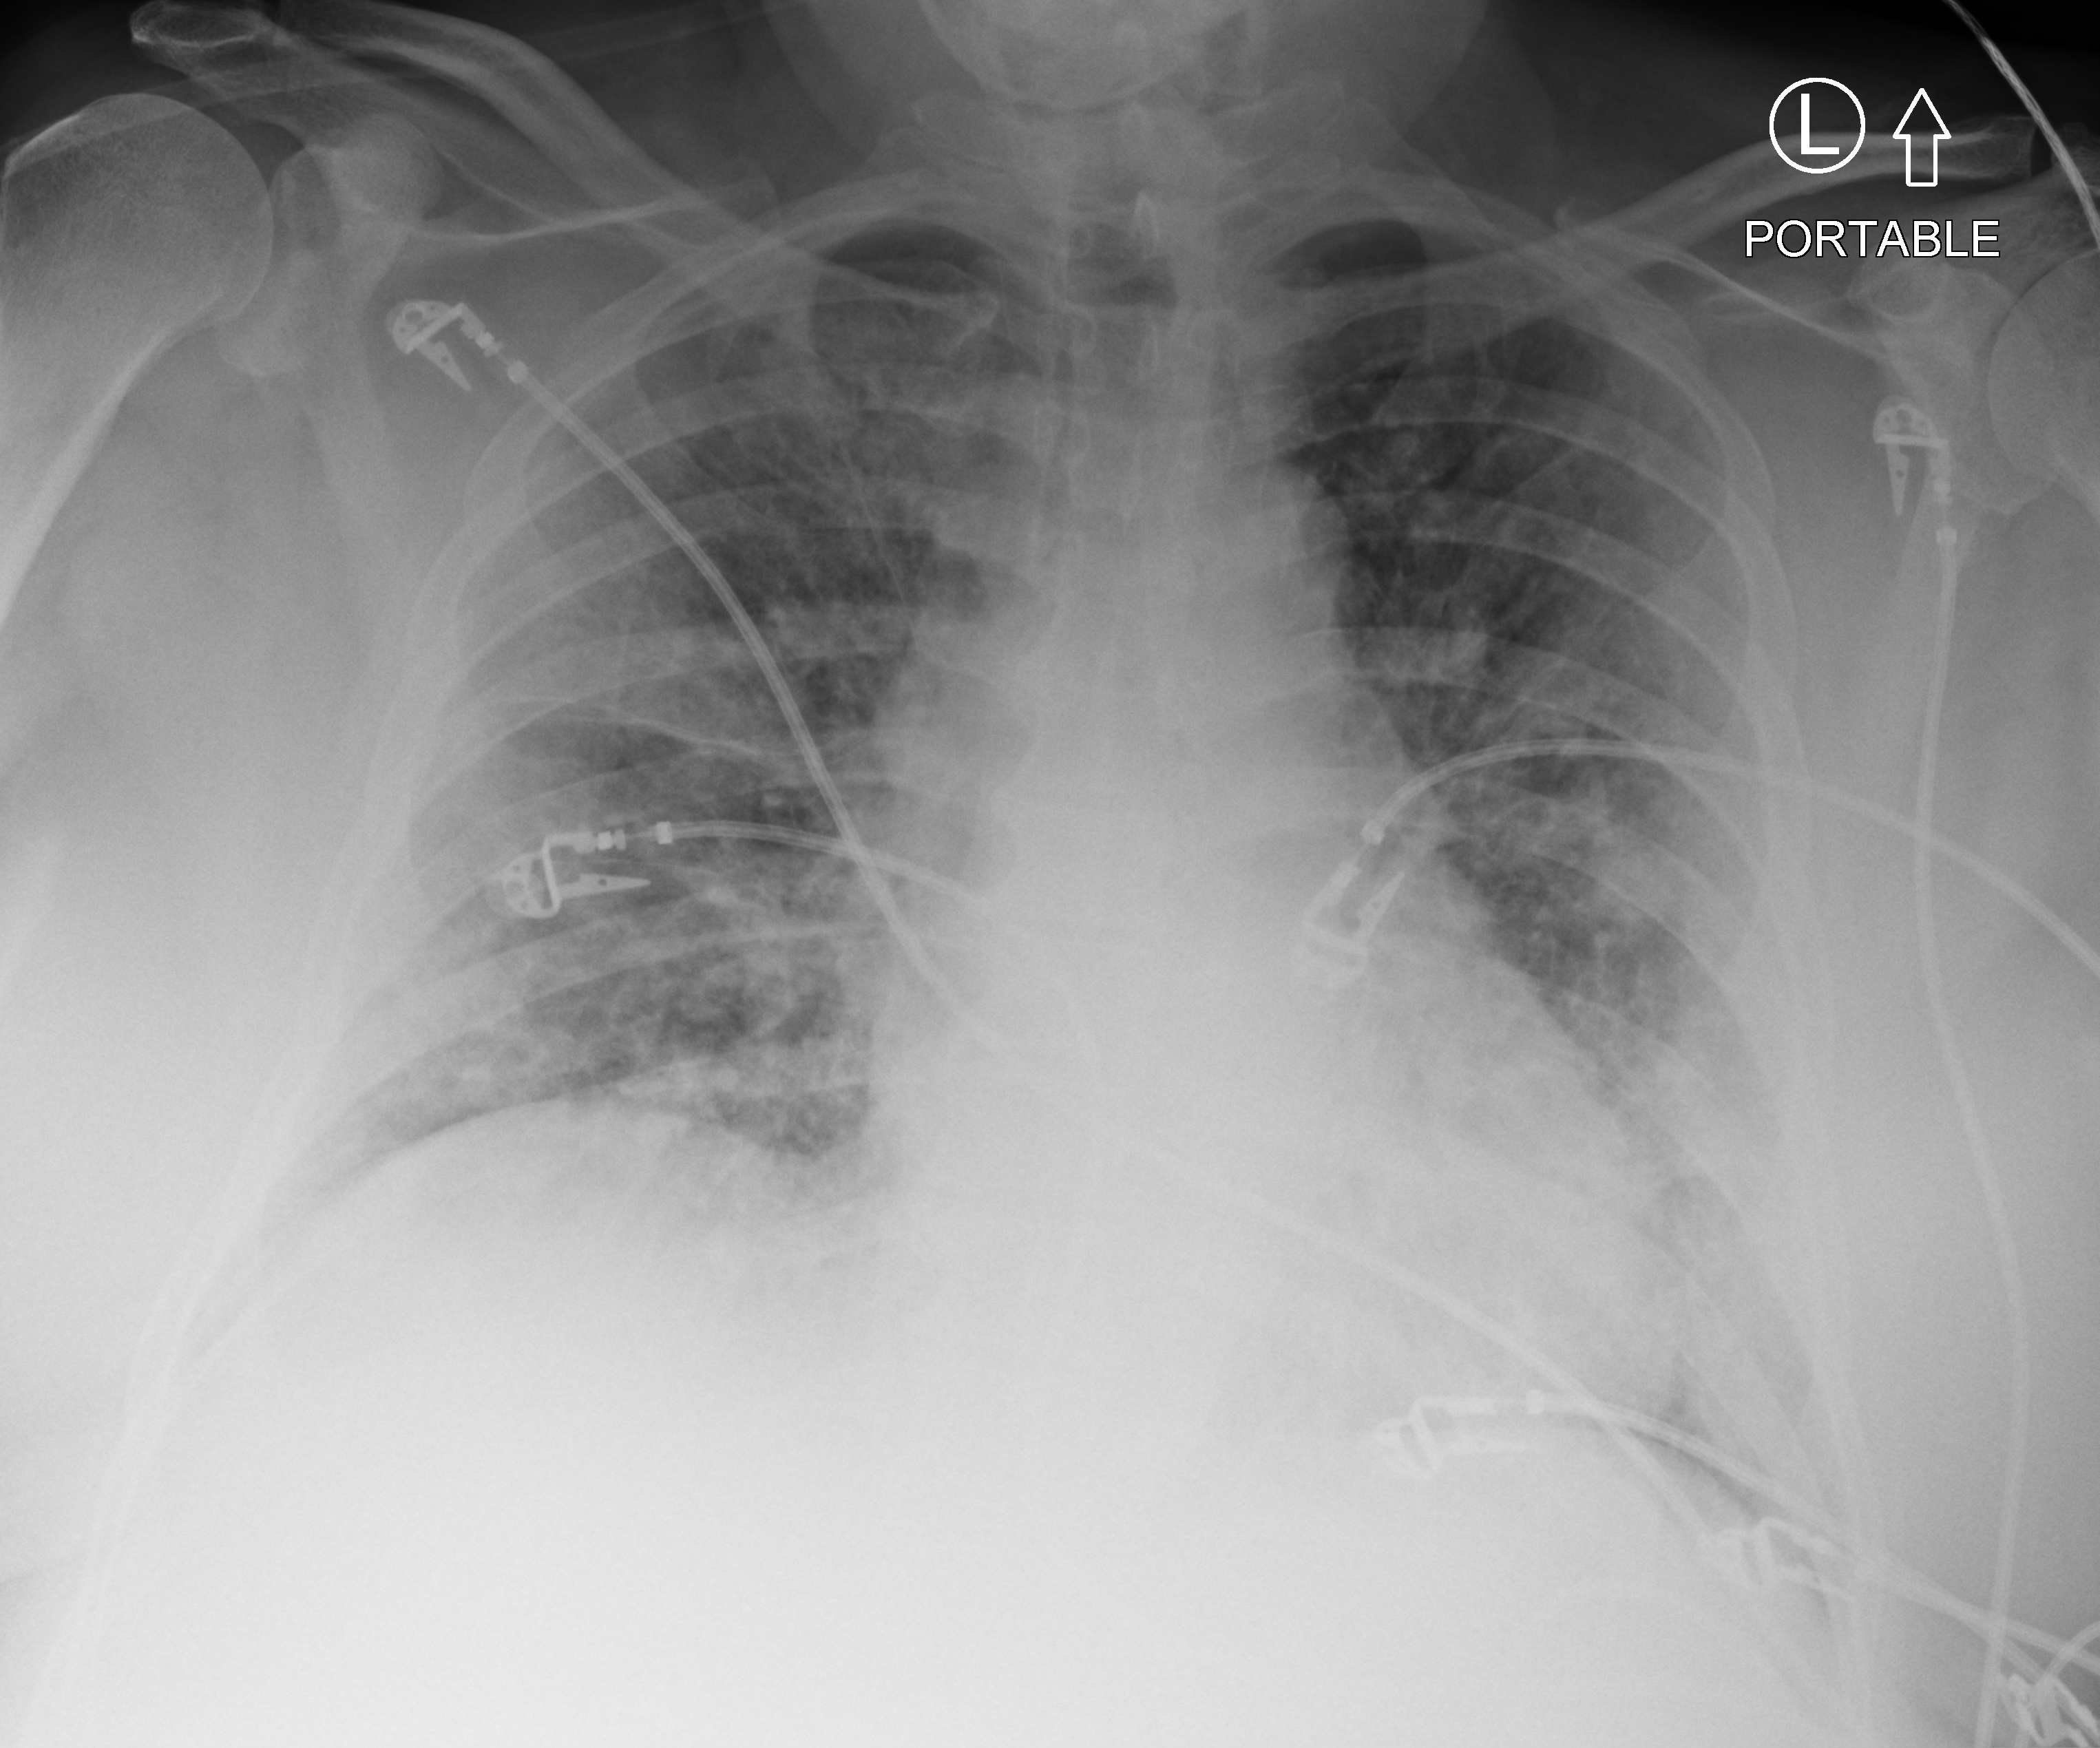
Frontal chest film.
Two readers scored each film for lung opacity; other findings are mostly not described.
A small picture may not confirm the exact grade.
Right lung: mixed opacity, mostly ground-glass, involving 25–75% (readers differ). Left lung: one reader saw mixed opacity, mostly consolidation, involving 51–75%; the other saw mixed opacity, mostly ground-glass, involving 51–75%.